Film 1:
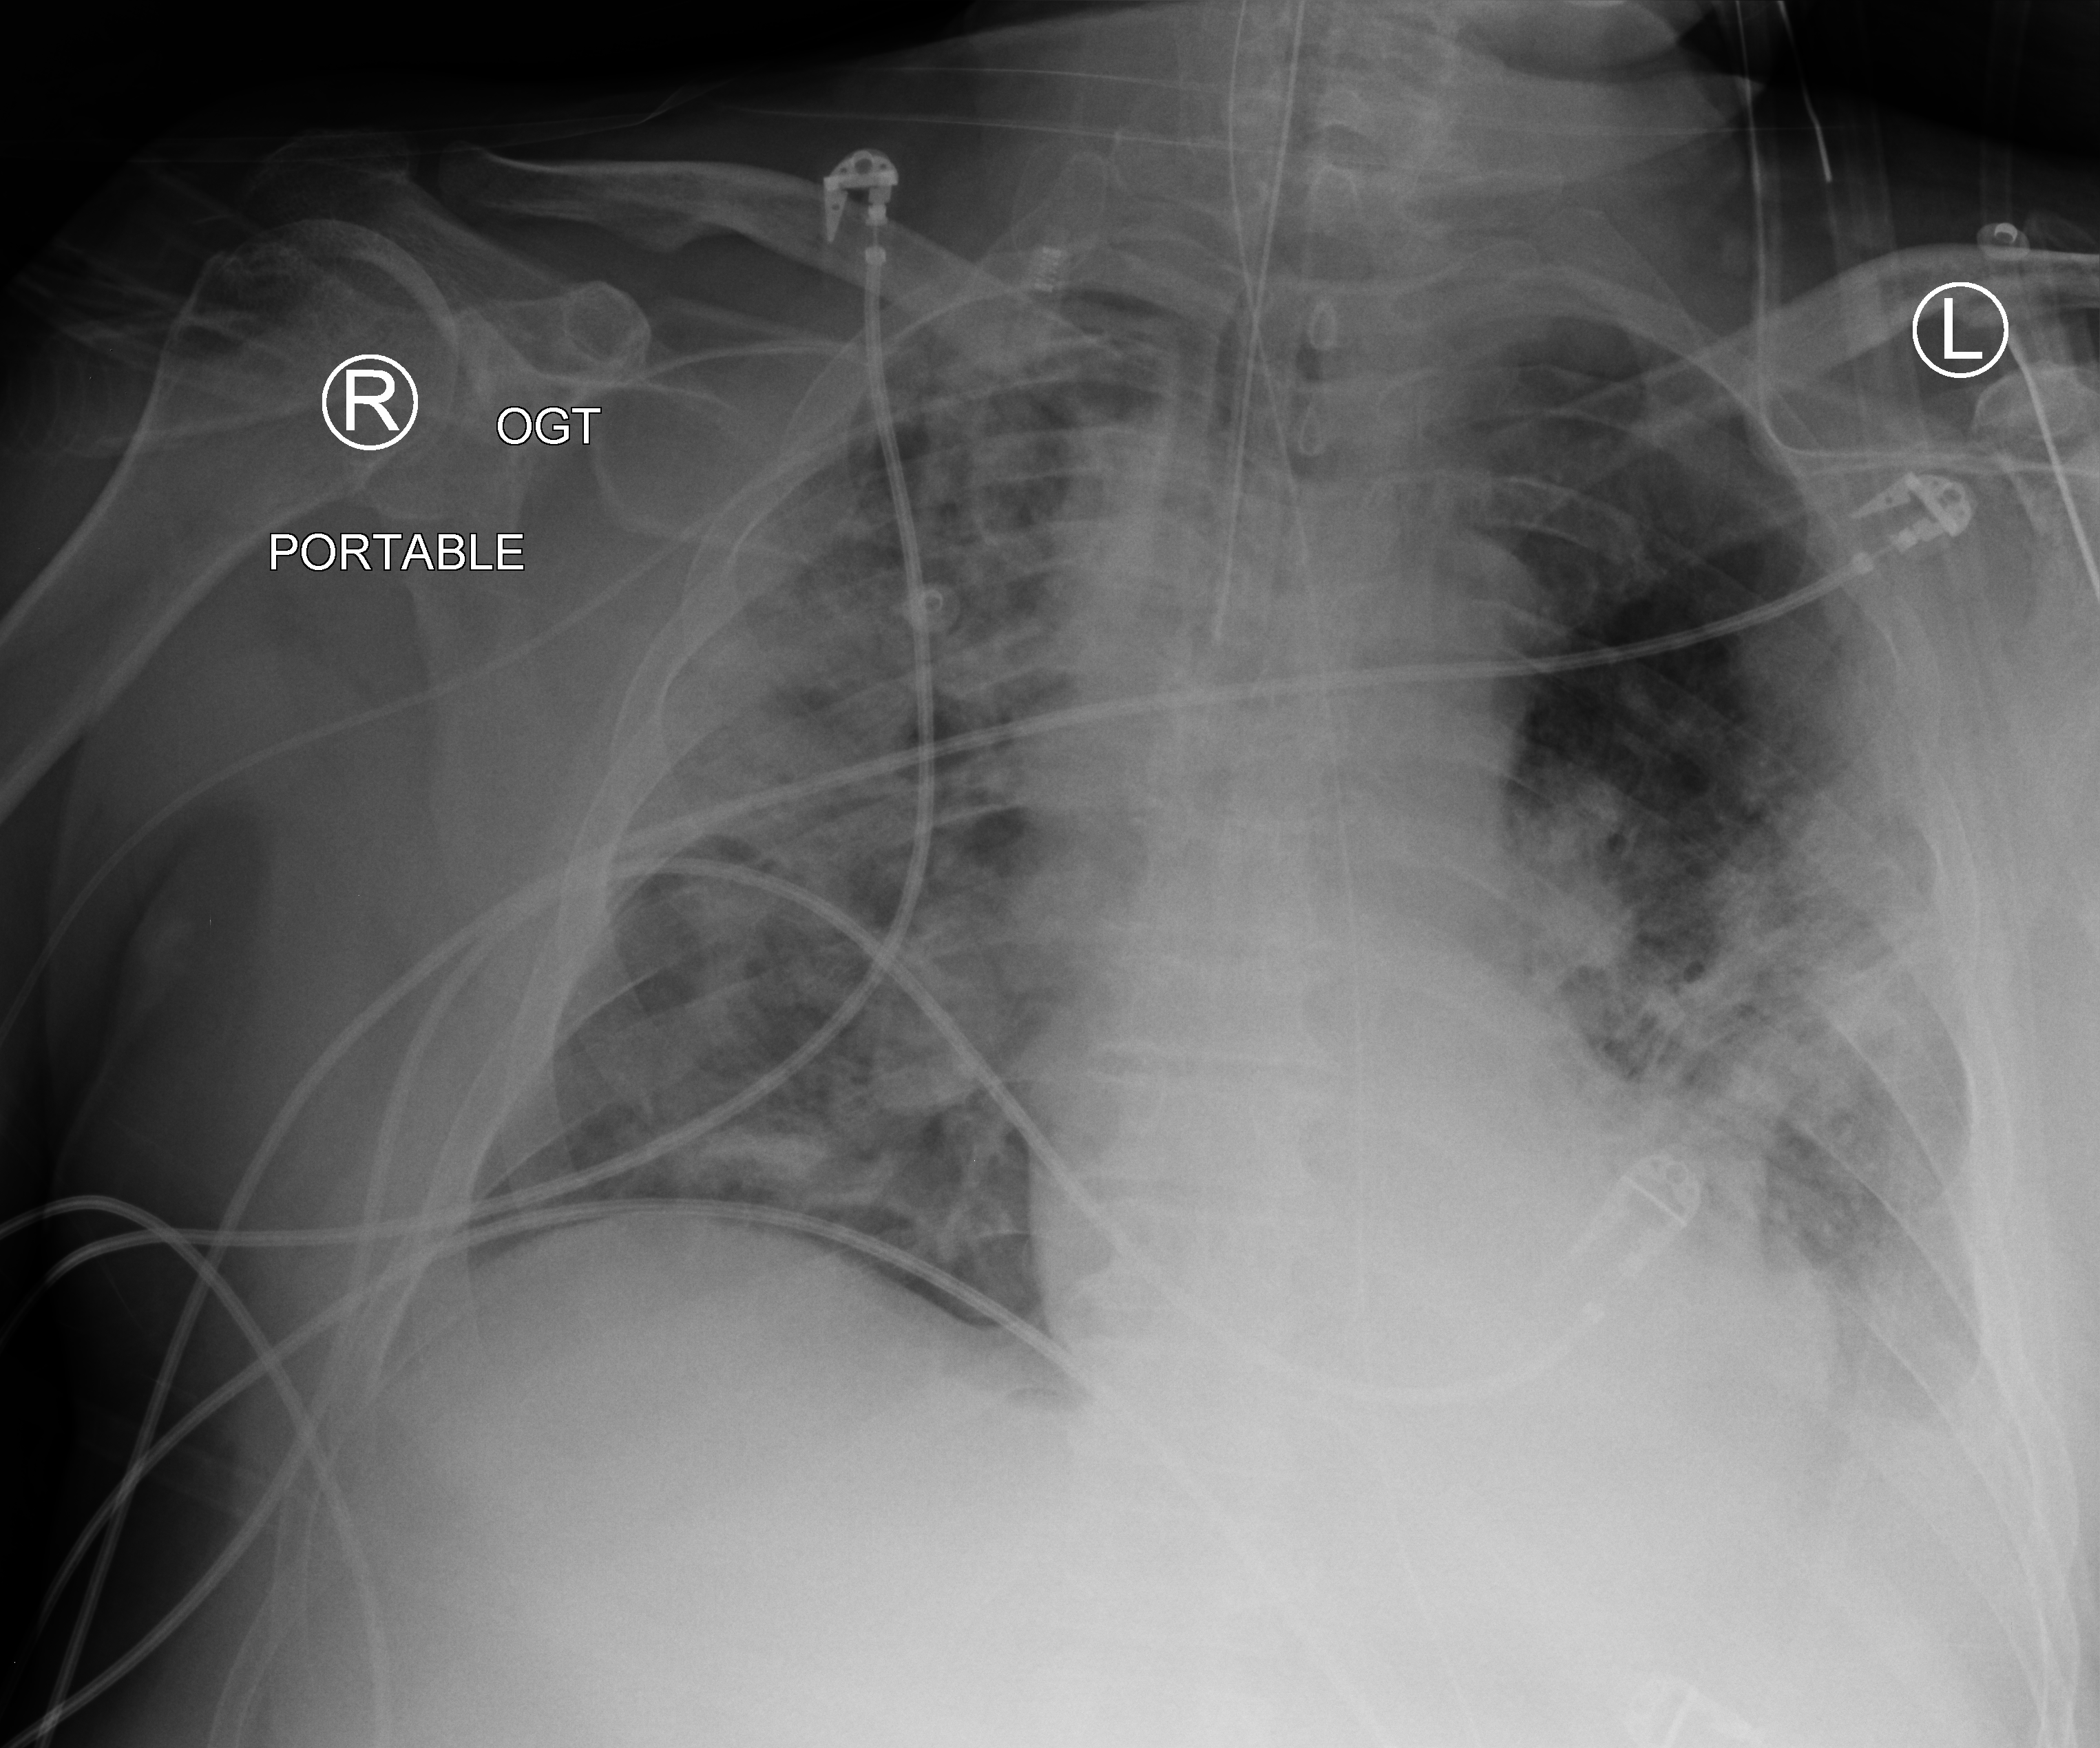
Frontal chest radiograph.
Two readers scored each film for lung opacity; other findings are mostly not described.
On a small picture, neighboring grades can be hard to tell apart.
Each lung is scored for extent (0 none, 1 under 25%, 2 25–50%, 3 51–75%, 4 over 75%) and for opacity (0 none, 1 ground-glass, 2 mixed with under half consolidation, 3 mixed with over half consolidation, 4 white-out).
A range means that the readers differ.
Right lung extent 4, opacity 3; left lung extent 3, opacity 3. Mean totals: extent 7 of 8, opacity 6 of 8.
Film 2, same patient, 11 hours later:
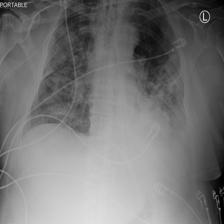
Right lung extent 4, opacity 3; left lung extent 3, opacity 3. Mean totals: extent 7 of 8, opacity 6 of 8.
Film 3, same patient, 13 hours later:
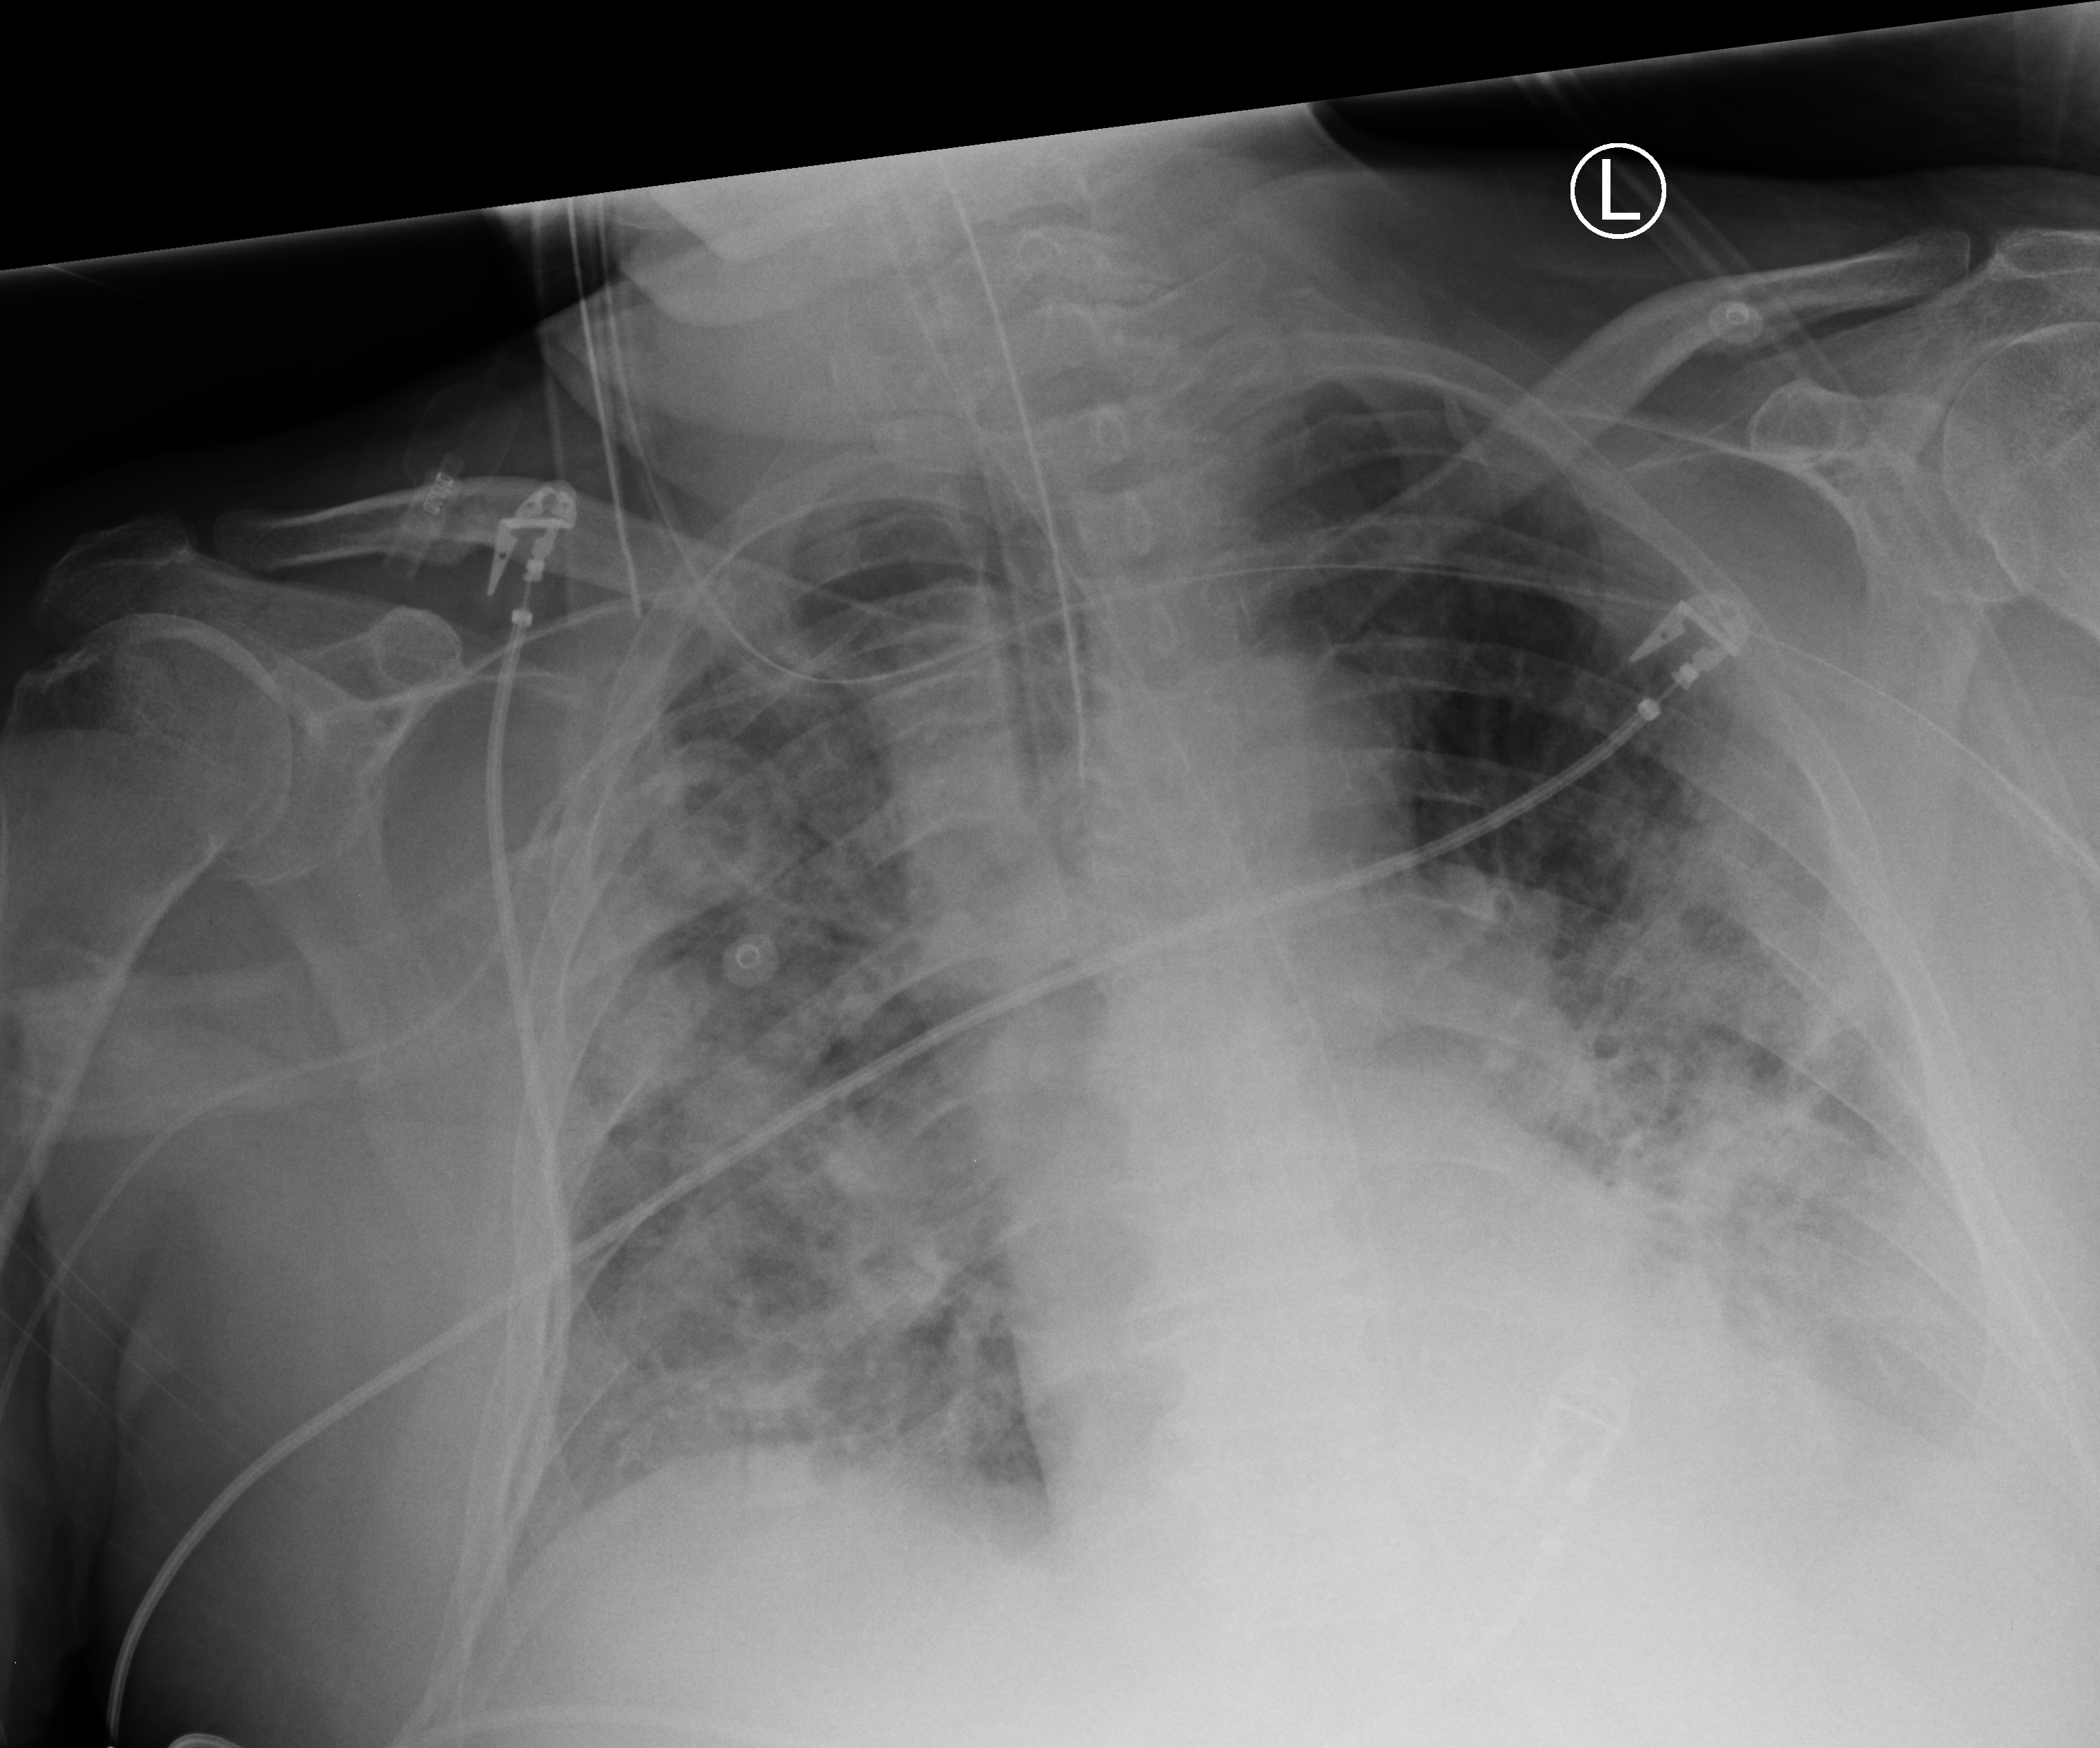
Right lung extent 4, opacity 3; left lung extent 3, opacity 3. Mean totals: extent 7 of 8, opacity 6 of 8.
The first and last films have the same mean total extent, 7 of 8.